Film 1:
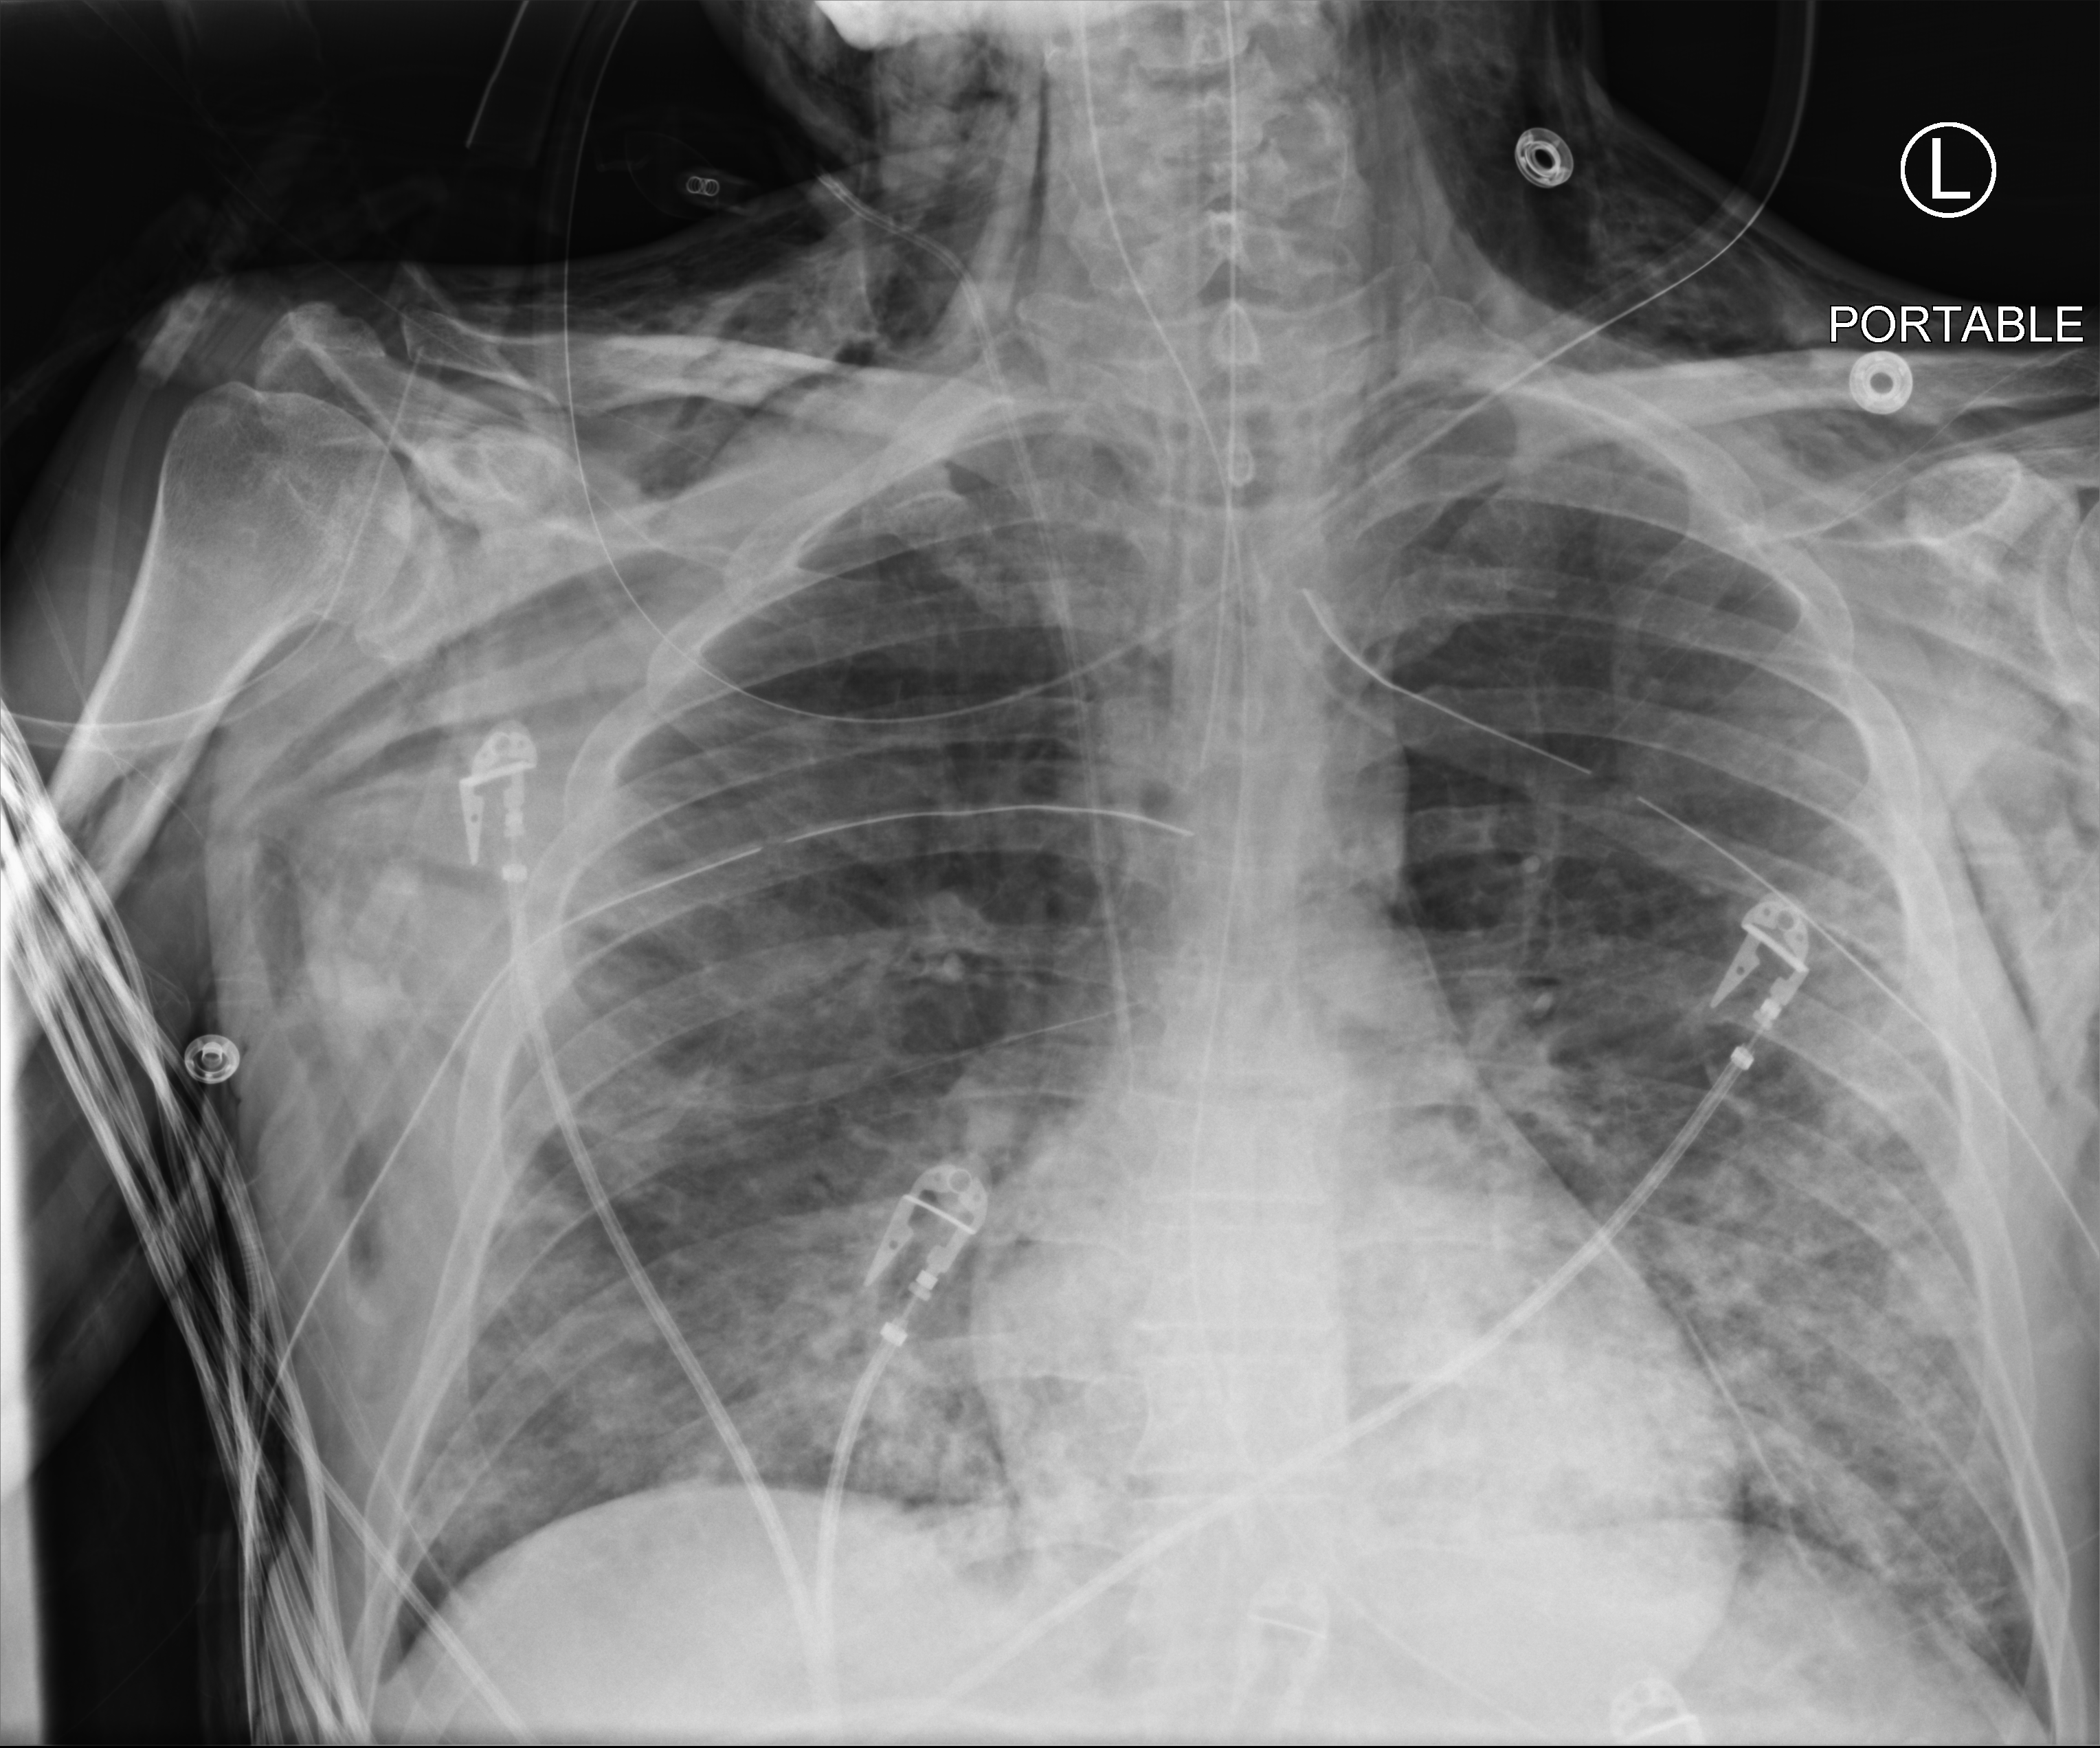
Chest X-ray, frontal view.
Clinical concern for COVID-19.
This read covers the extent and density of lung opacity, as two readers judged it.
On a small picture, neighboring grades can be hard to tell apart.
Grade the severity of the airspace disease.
Right lung: ground-glass opacity, involving 25–75% (readers differ). Left lung: mixed opacity, mostly ground-glass, involving 25–75% (readers differ).
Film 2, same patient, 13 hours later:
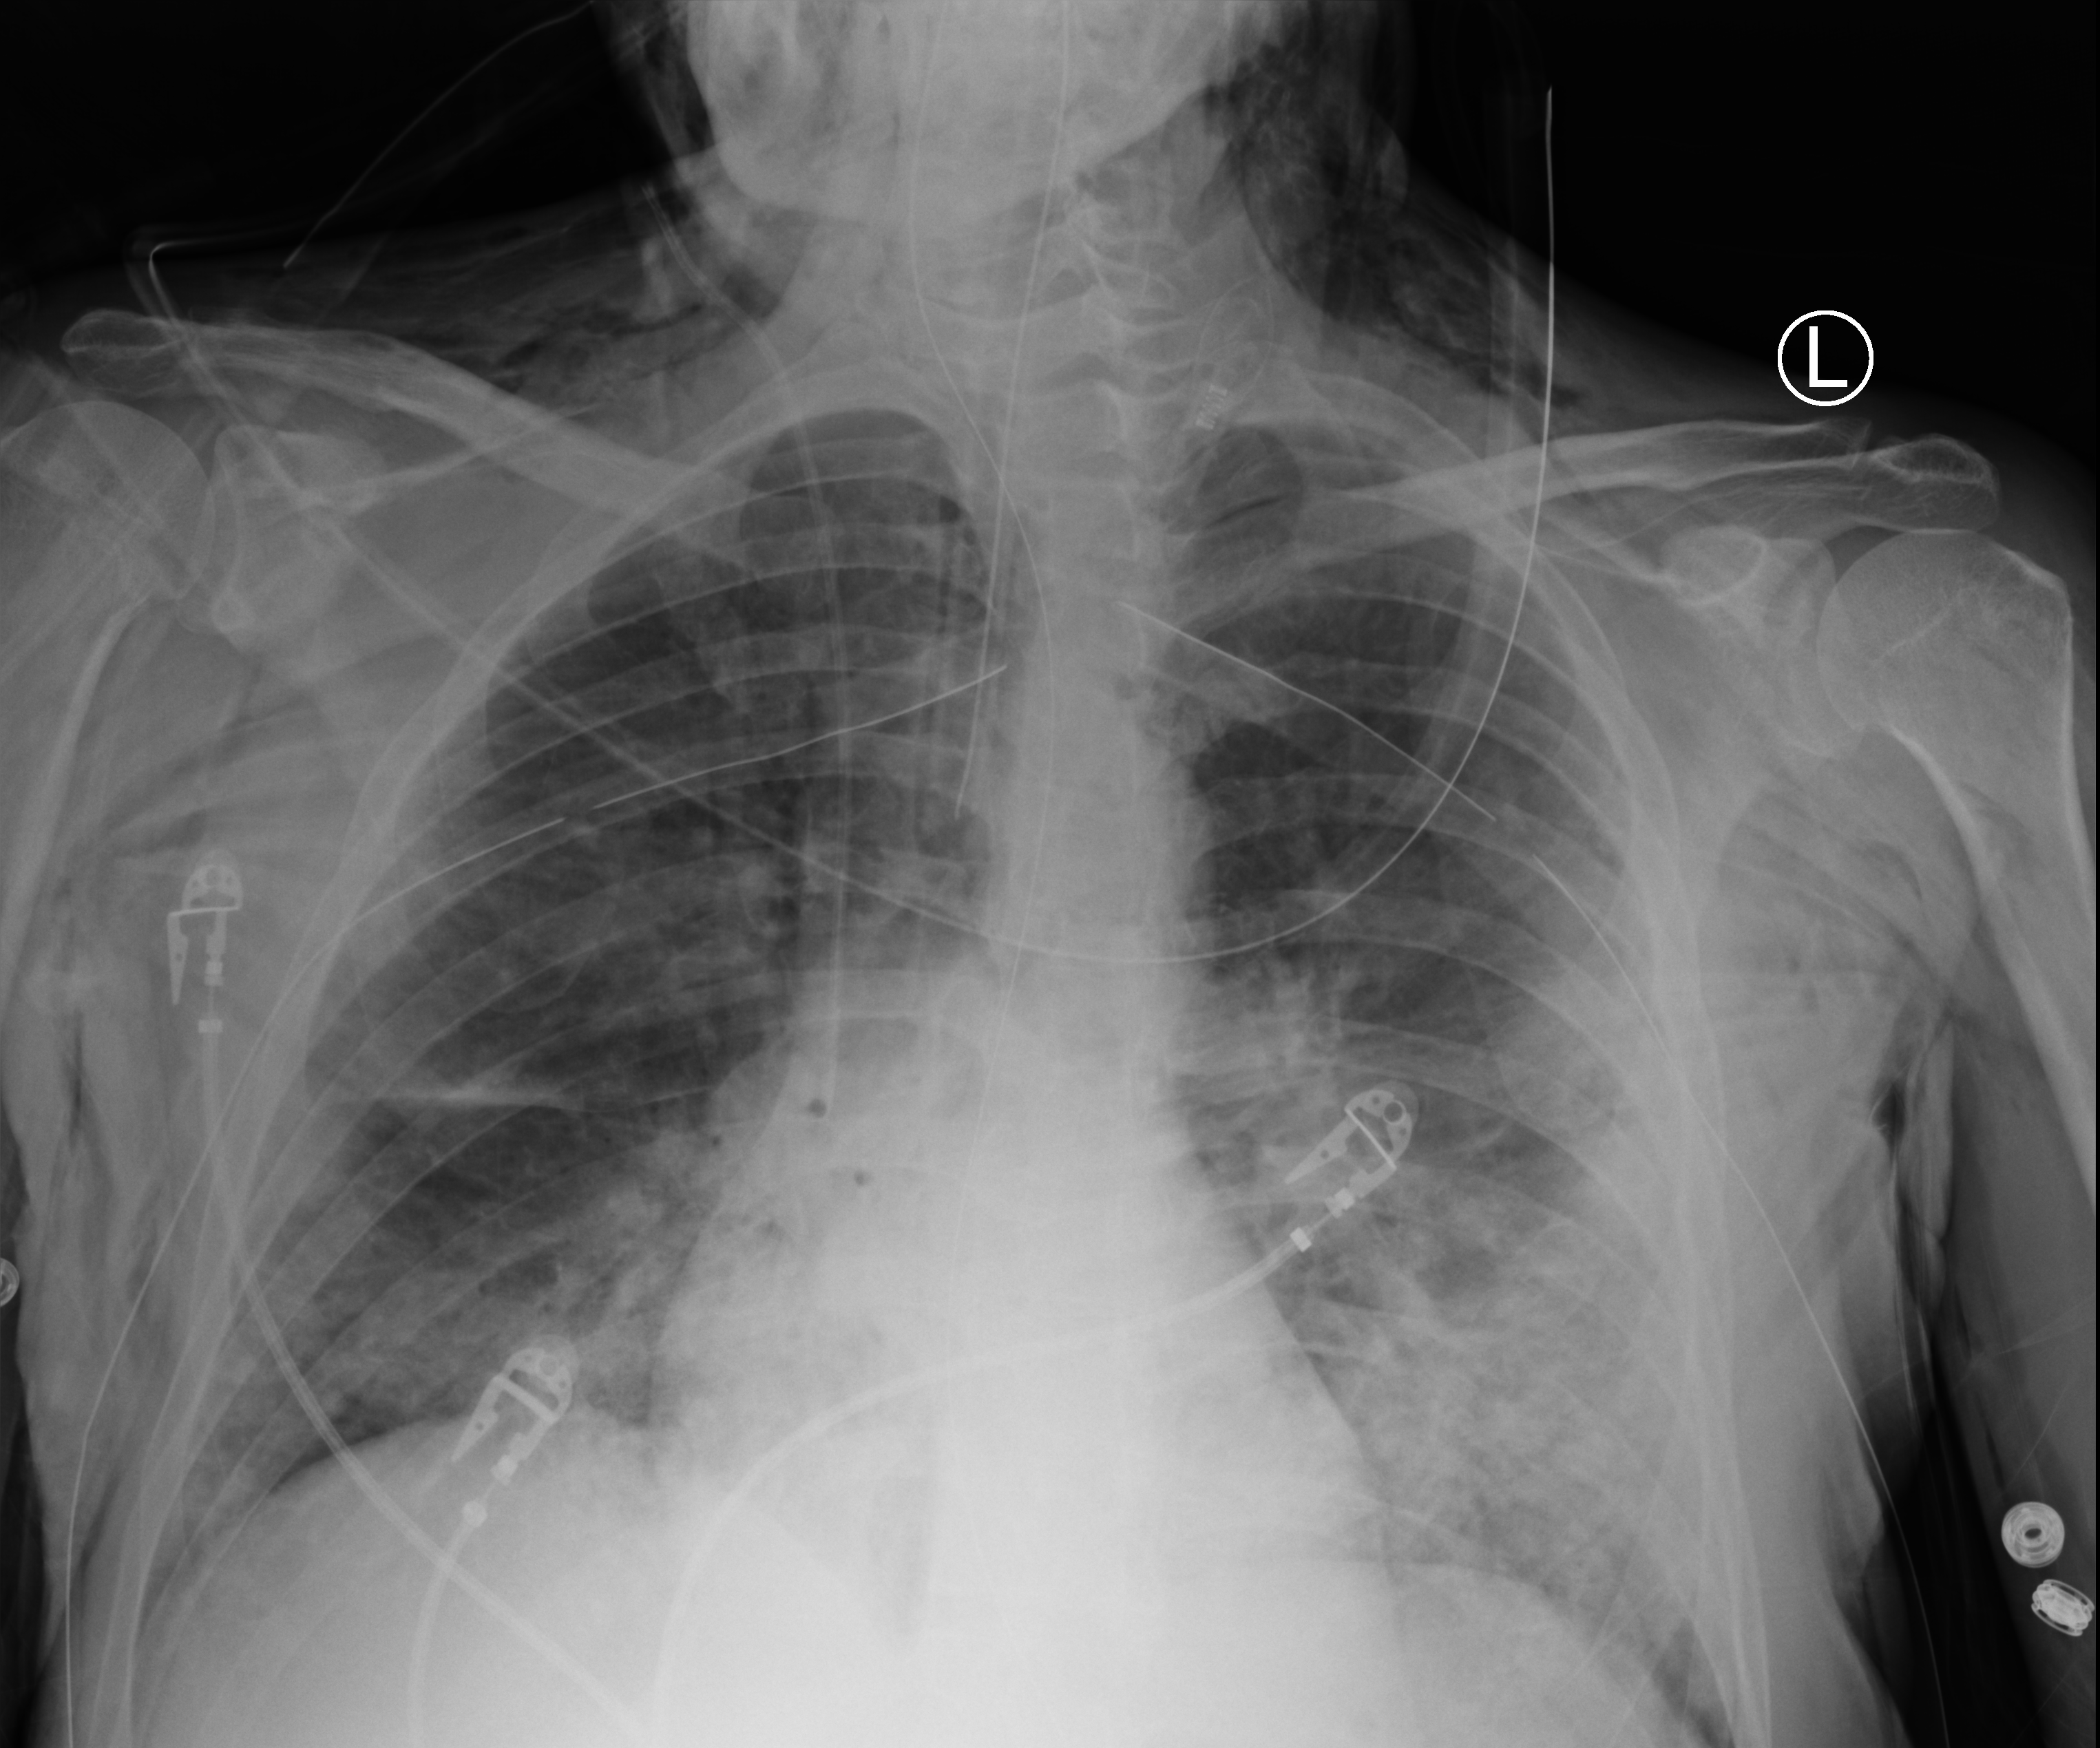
Right lung: ground-glass opacity, involving 25–75% (readers differ). Left lung: mixed opacity, mostly consolidation, involving 25–75% (readers differ).
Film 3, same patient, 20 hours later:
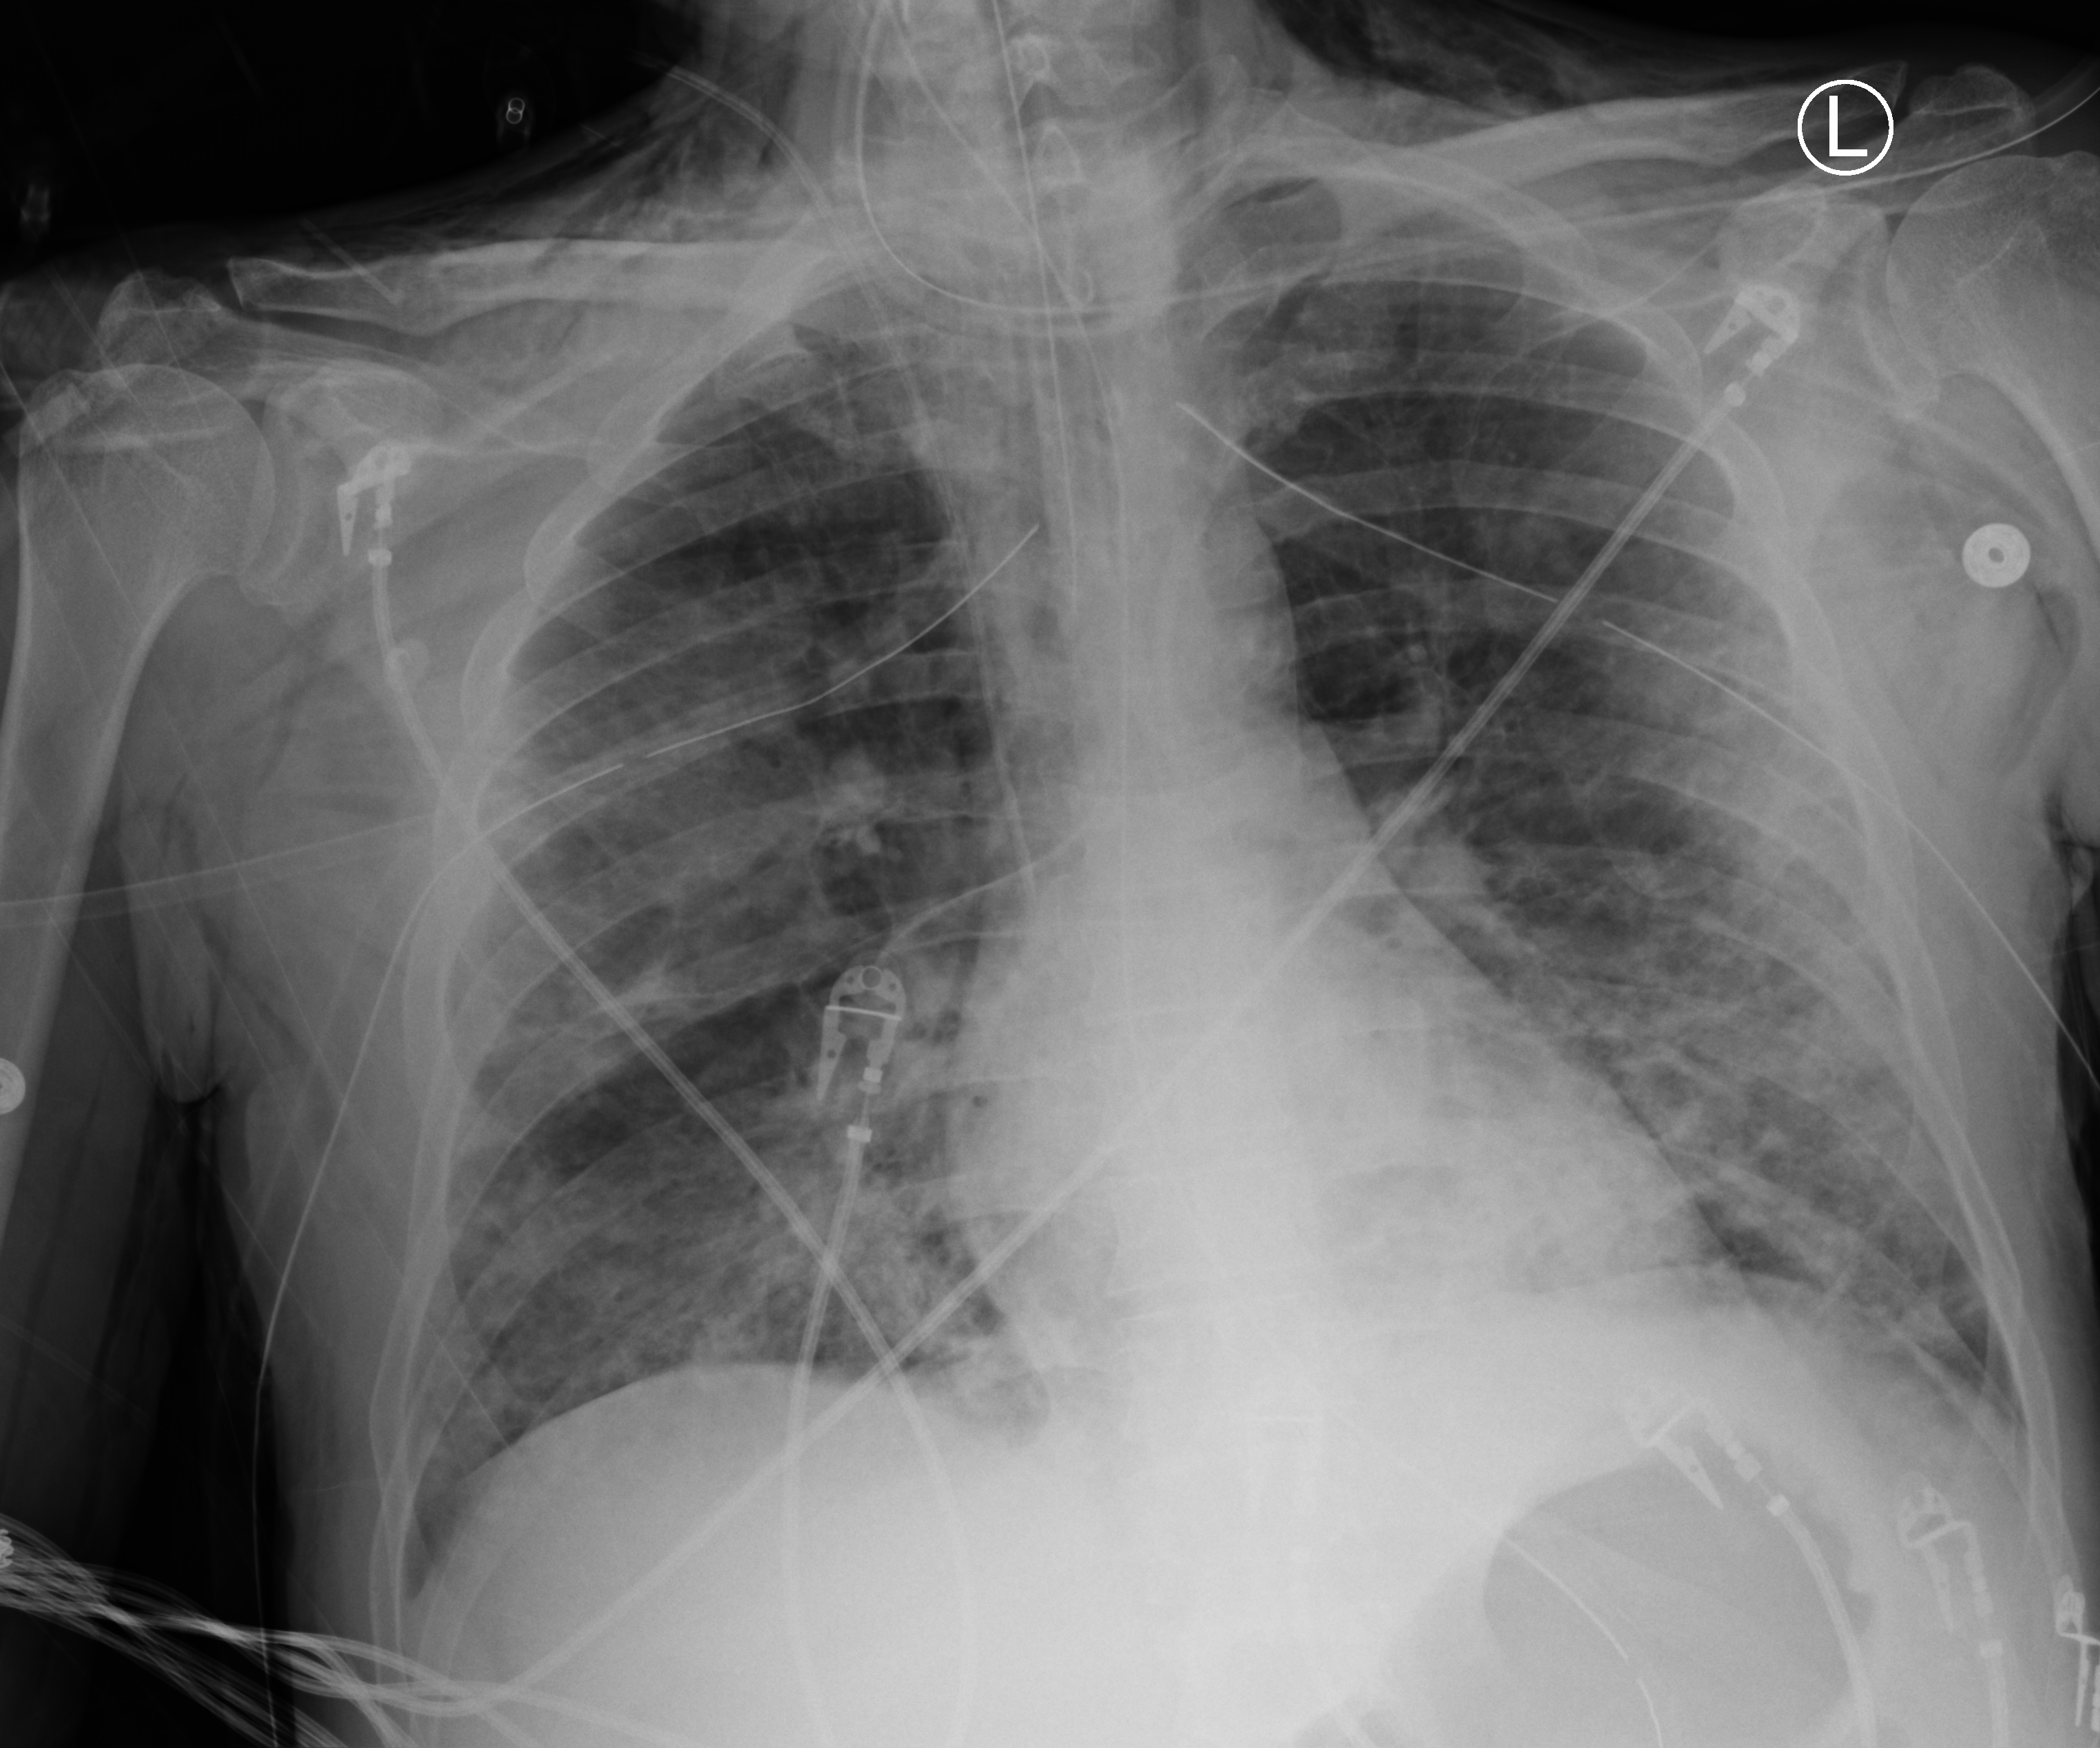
Right lung: one reader saw ground-glass opacity, involving 51–75%; the other saw mixed opacity, mostly ground-glass, involving 51–75%. Left lung: mixed opacity, mostly ground-glass, involving 25–75% (readers differ).
Mean total extent rose from 5 of 8 on the first film to 5.5 on the last.